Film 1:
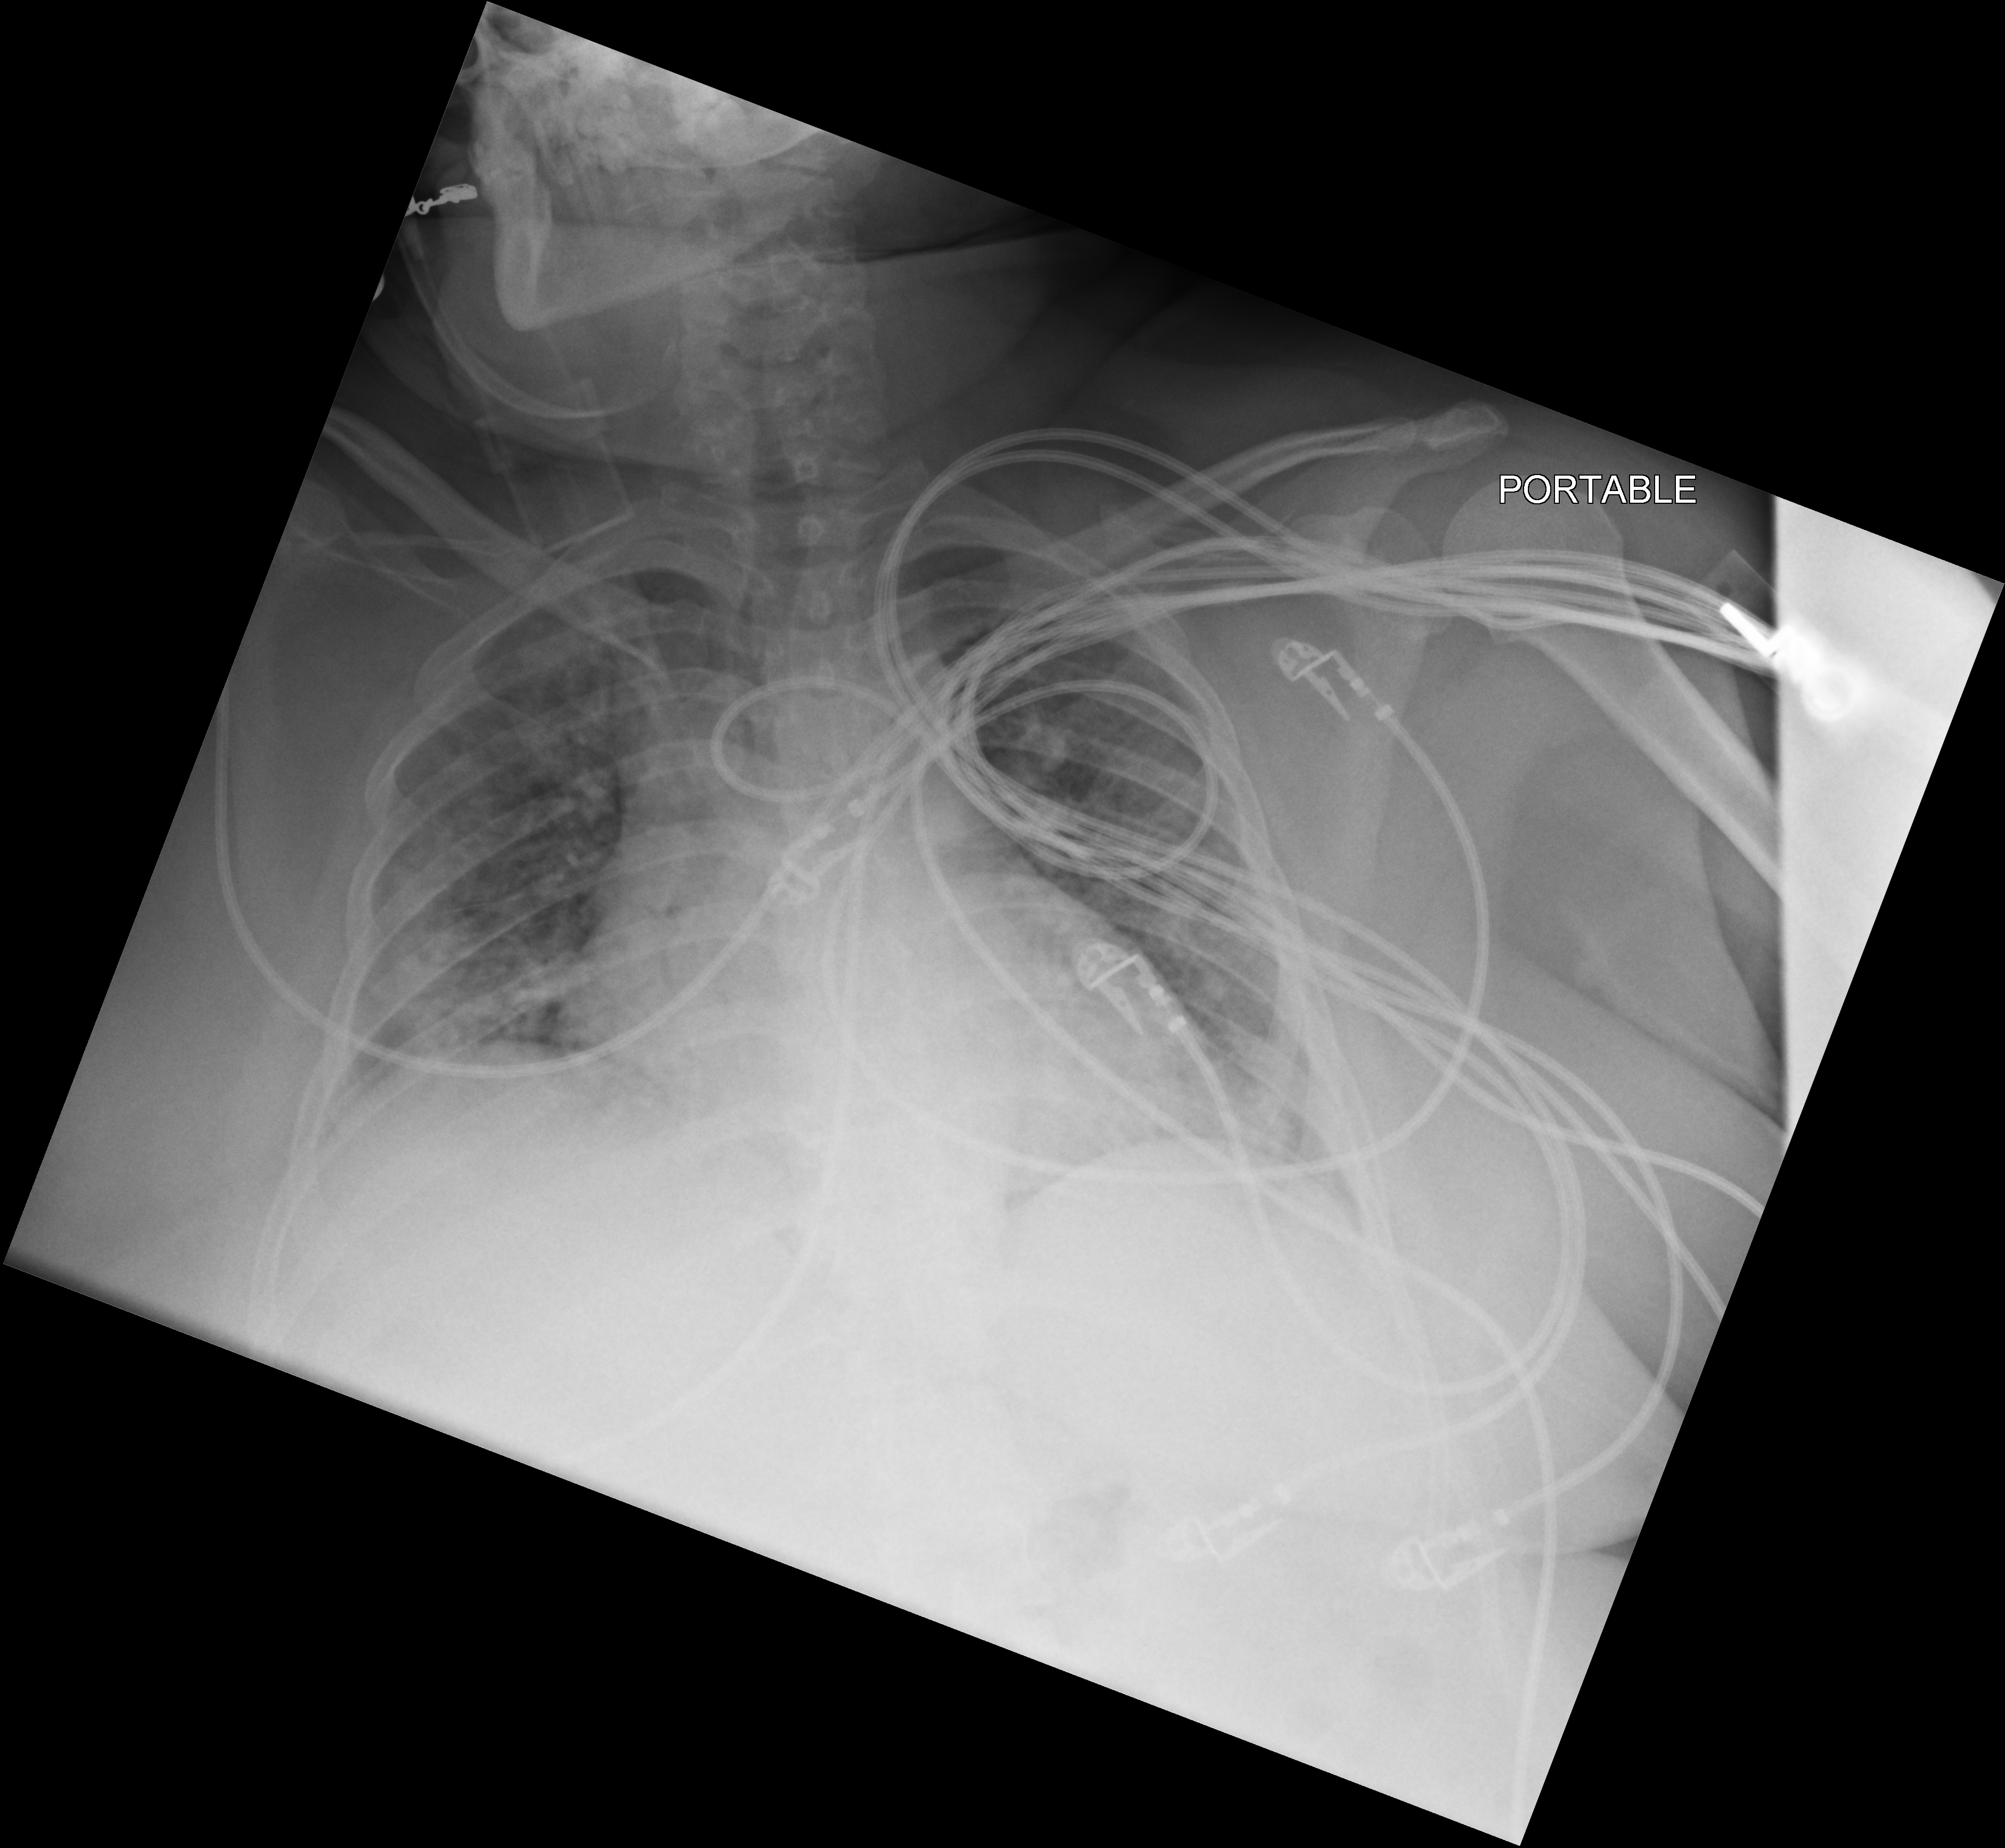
Chest X-ray, frontal view.
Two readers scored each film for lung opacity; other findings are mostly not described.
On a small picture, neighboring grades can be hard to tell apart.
Right lung: mixed opacity, mostly ground-glass, involving 51–100% (readers differ). Left lung: one reader saw ground-glass opacity, involving 25–50%; the other saw mixed opacity, mostly ground-glass, involving 25–50%.
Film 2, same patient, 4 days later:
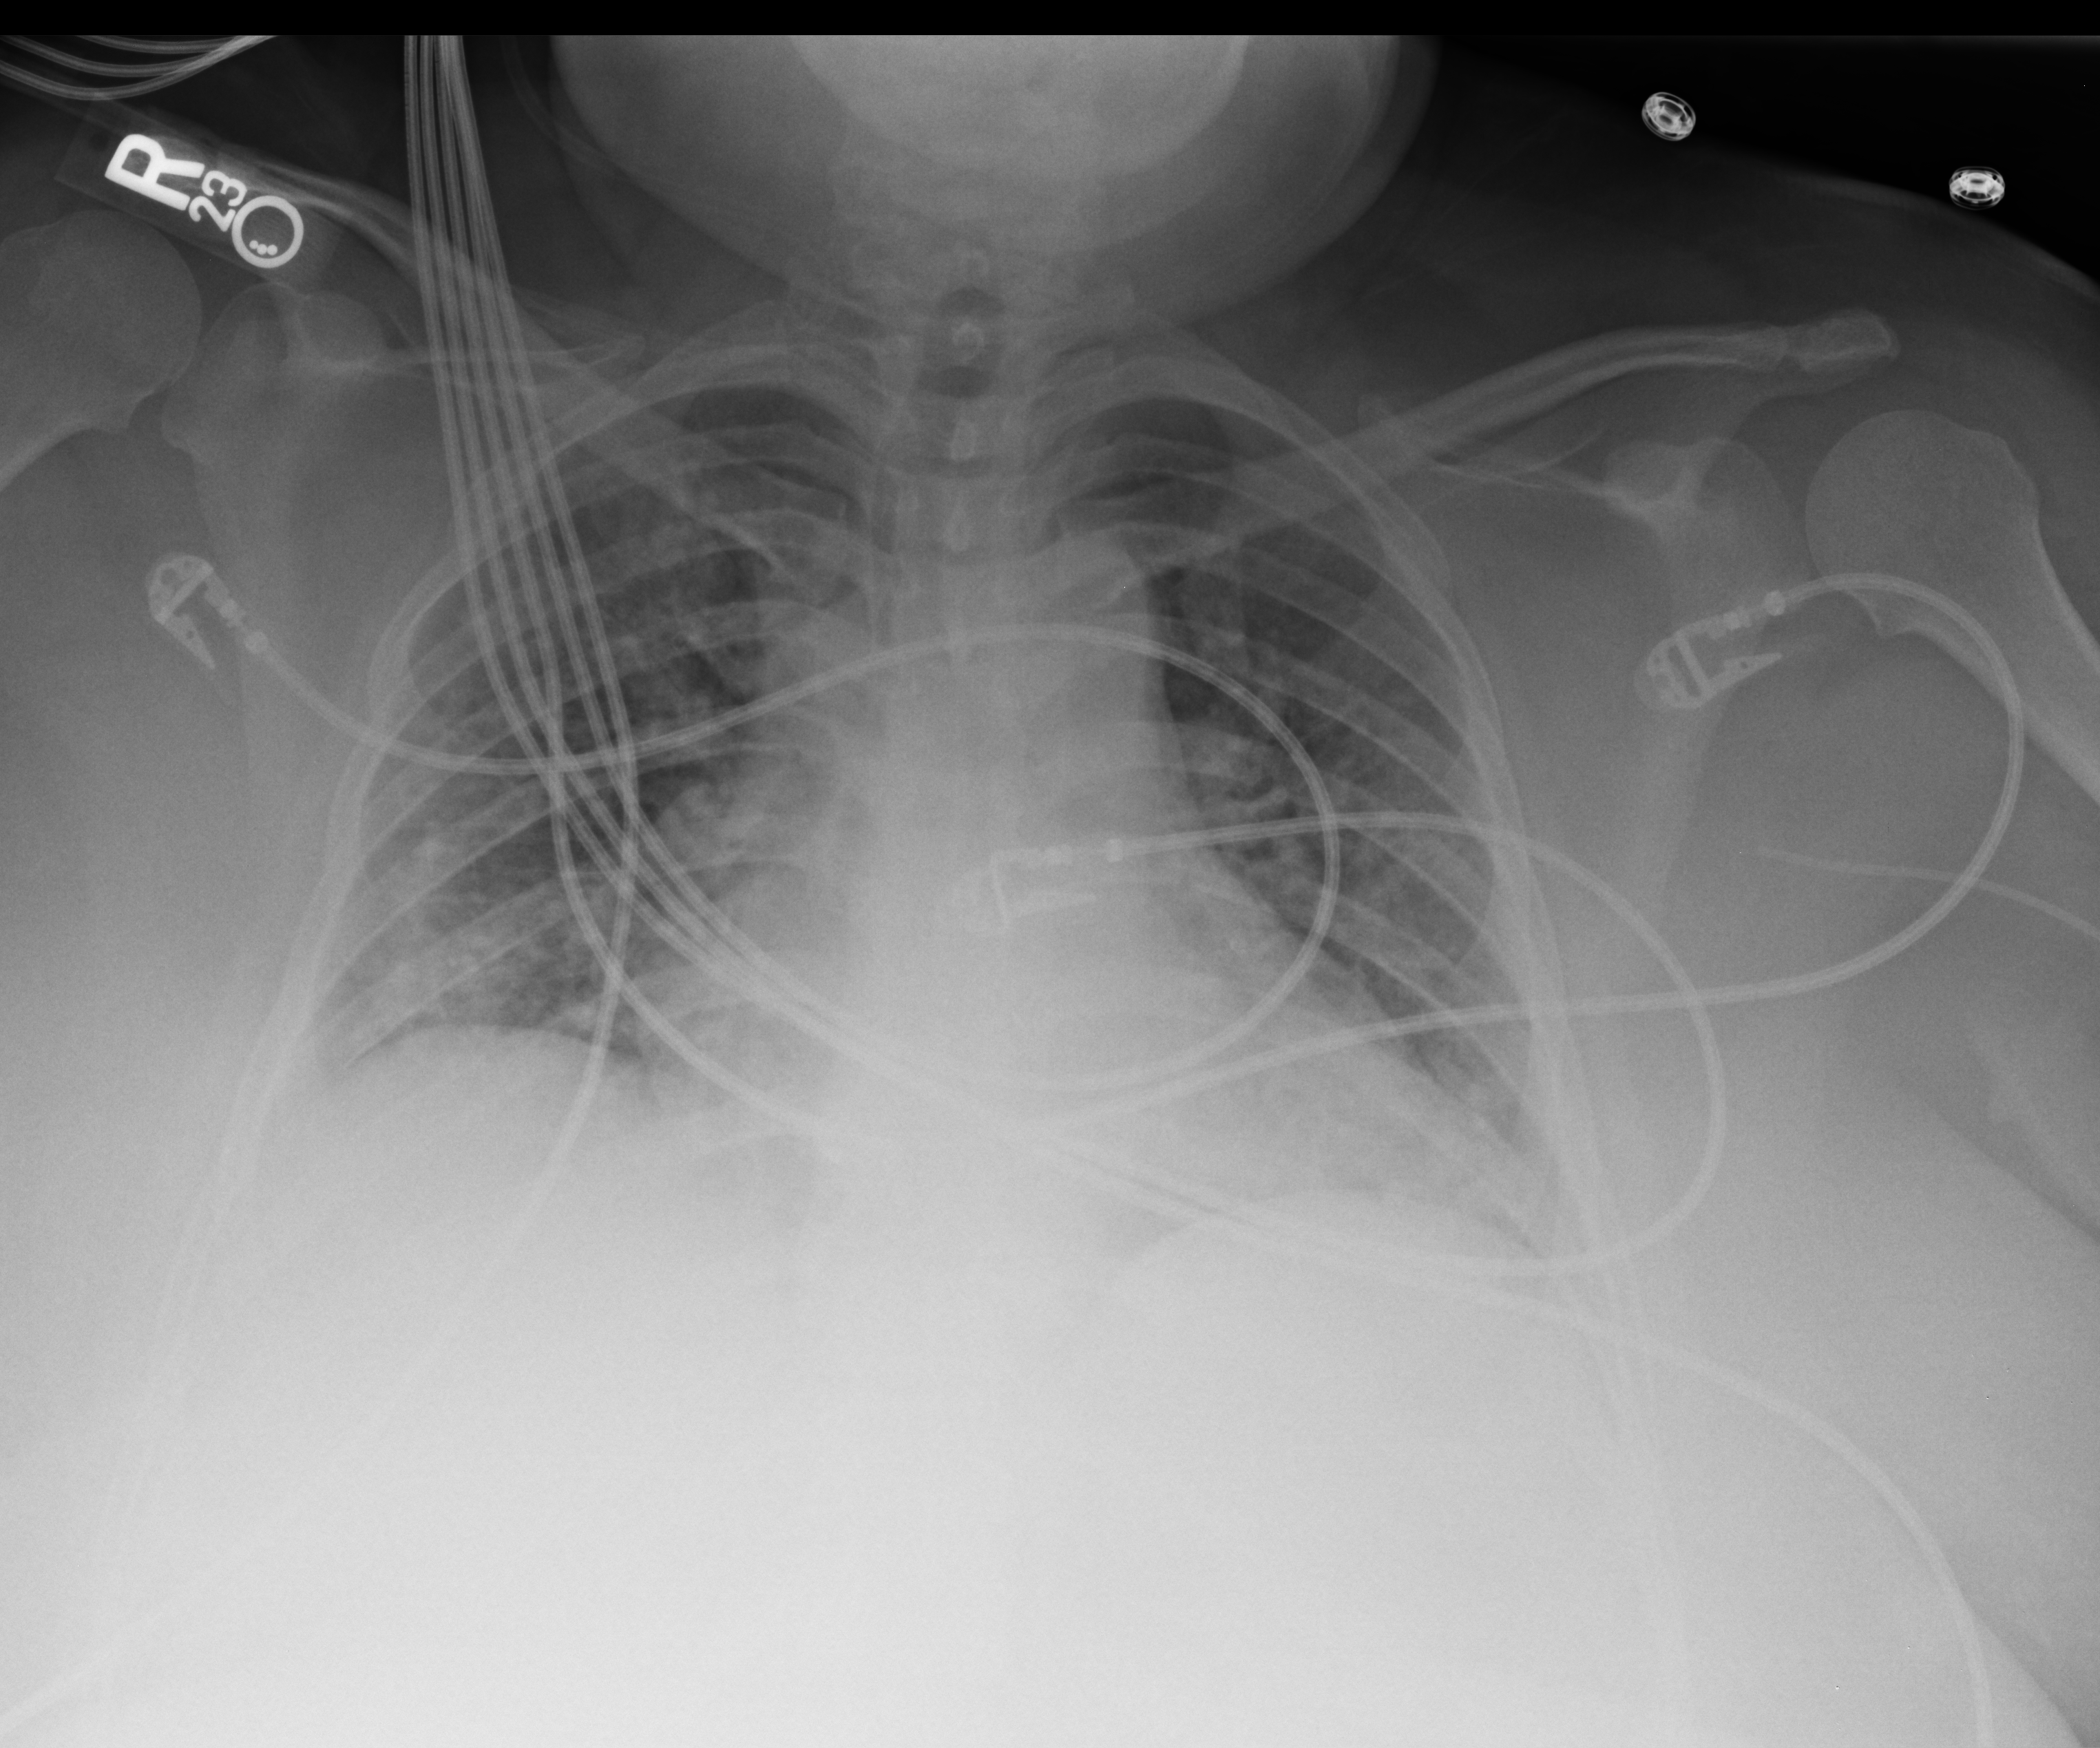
Right lung: one reader saw mixed opacity, mostly ground-glass, involving 25–50%; the other saw mixed opacity, mostly ground-glass, involving over 75%. Left lung: mixed opacity, mostly ground-glass, involving 25–50%.
Mean total extent fell from 5.5 of 8 on the first film to 5 on the last.